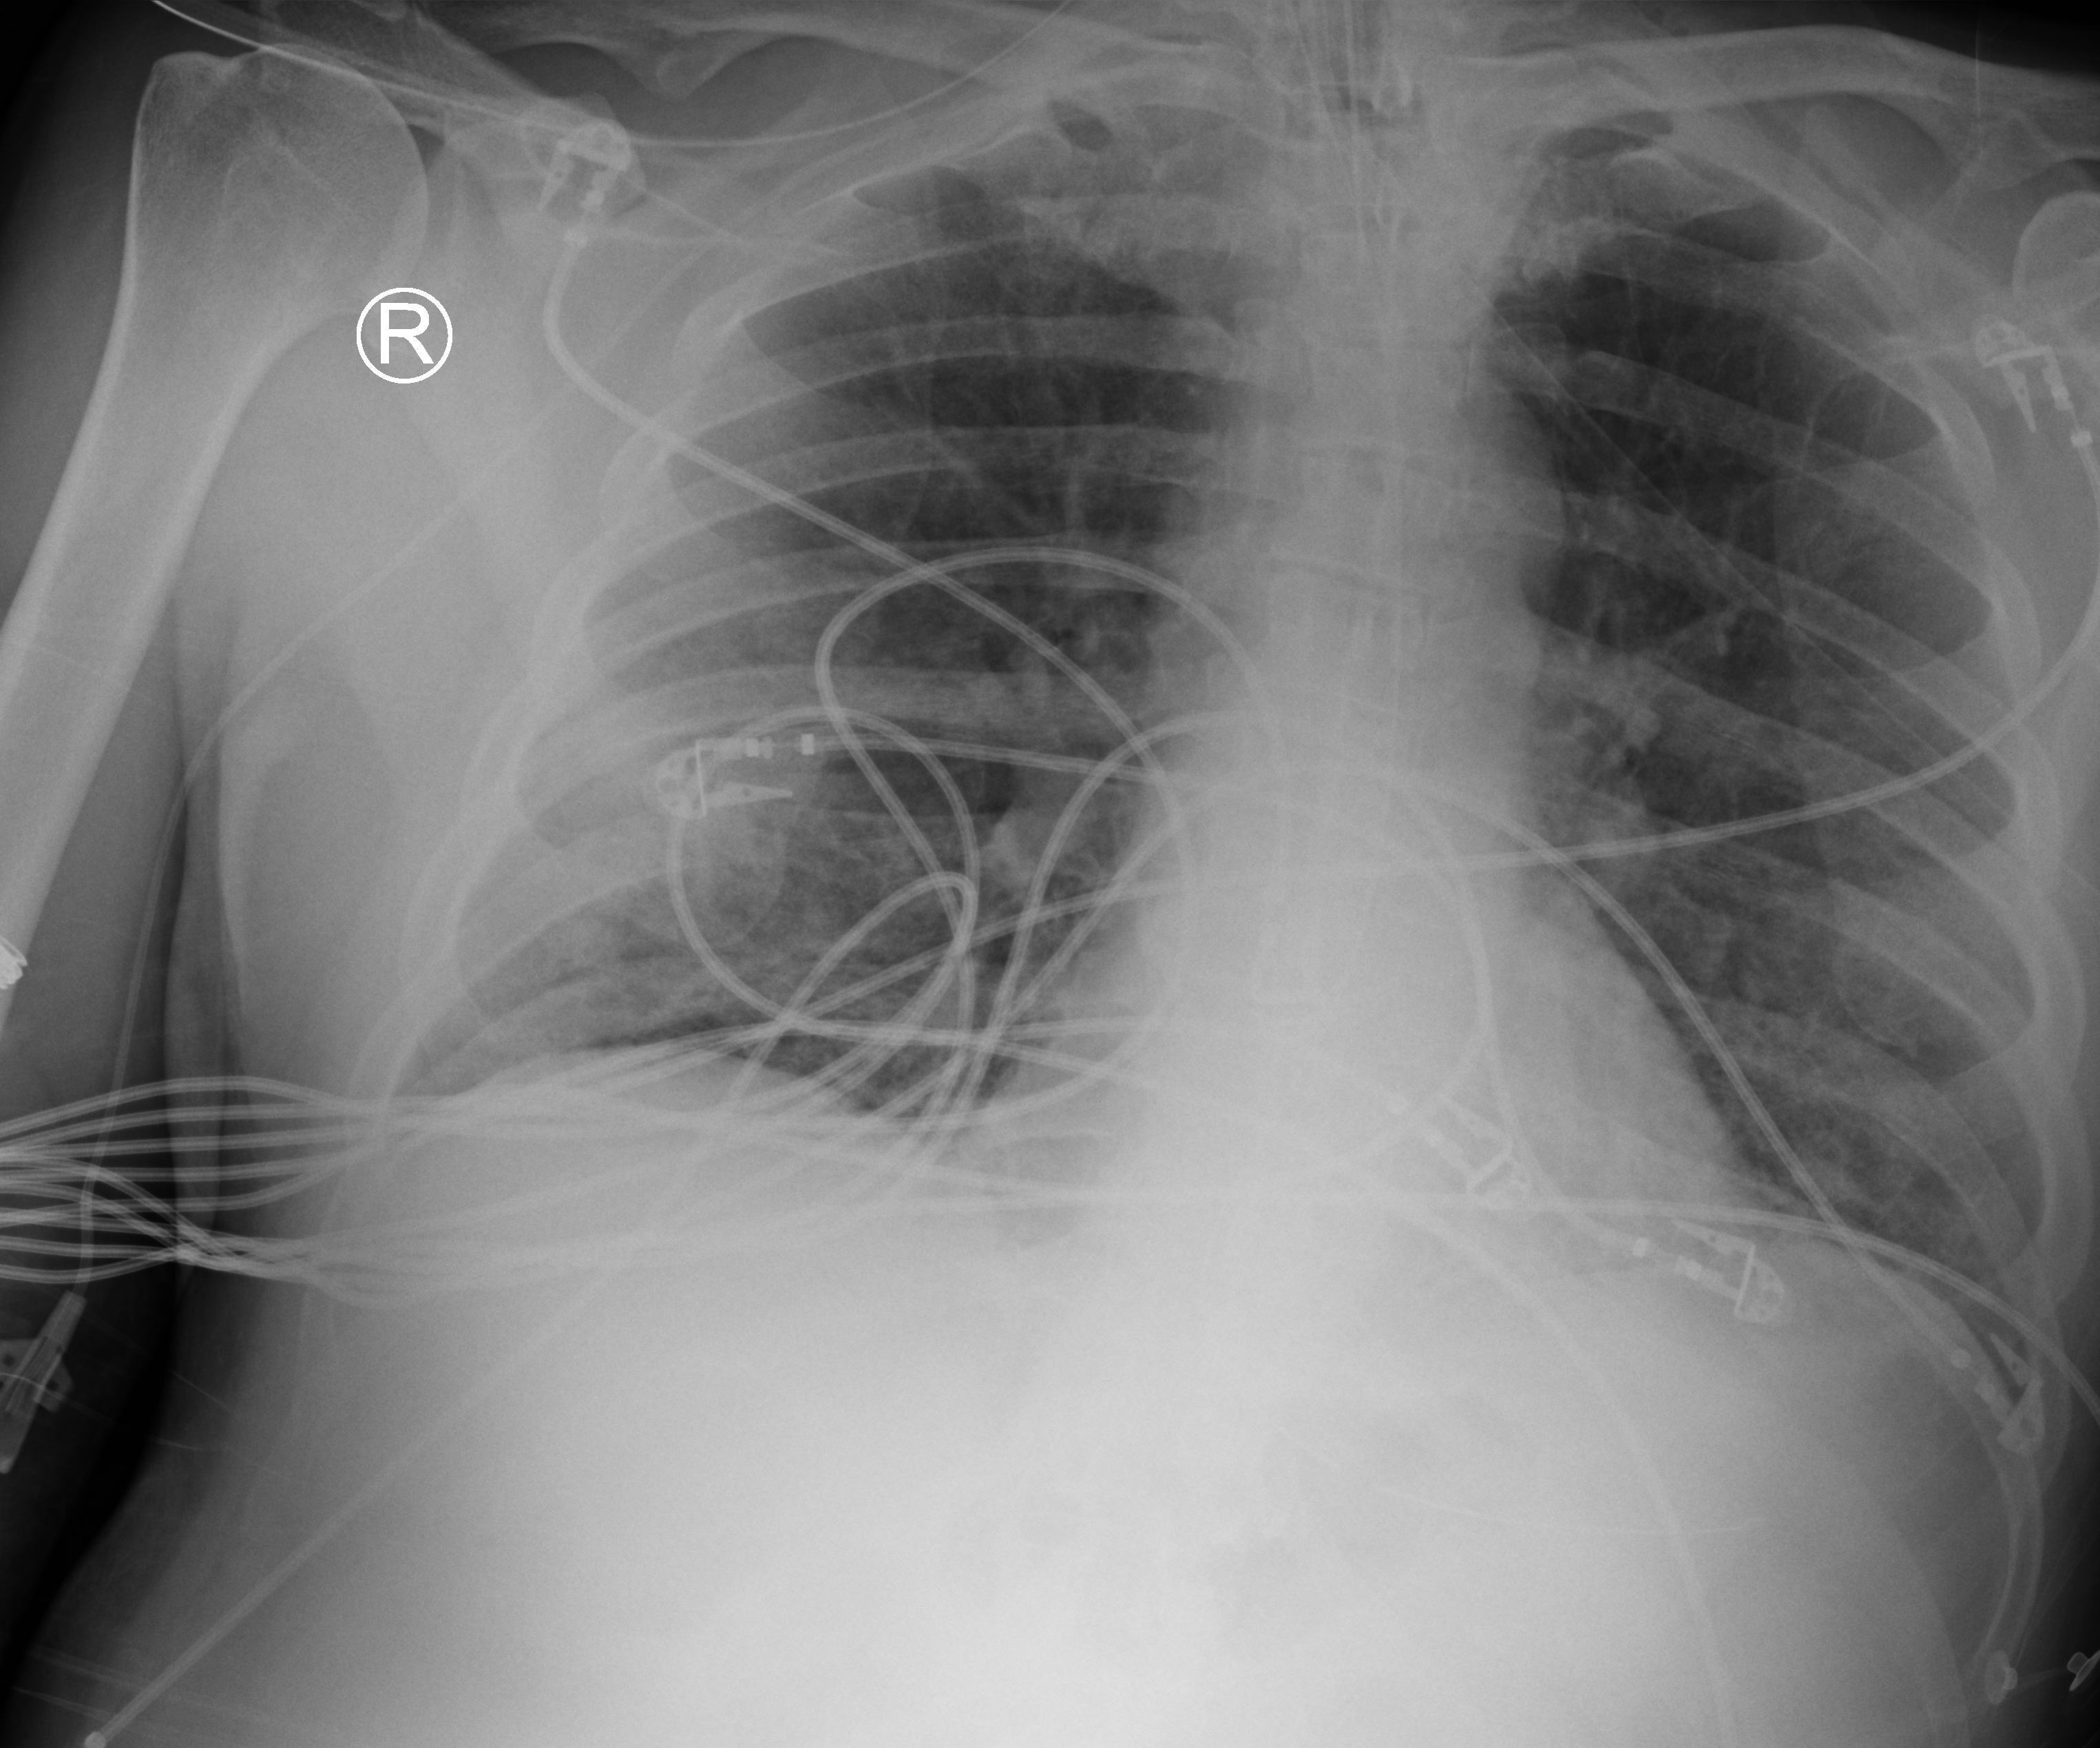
Chest X-ray, frontal view.
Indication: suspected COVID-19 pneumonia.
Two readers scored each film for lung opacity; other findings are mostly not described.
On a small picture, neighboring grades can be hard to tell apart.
Right lung: ground-glass opacity, involving up to 50% (readers differ). Left lung: ground-glass opacity, involving 25–50%.